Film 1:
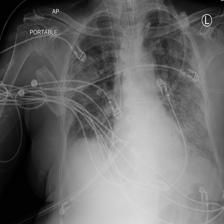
Frontal chest radiograph.
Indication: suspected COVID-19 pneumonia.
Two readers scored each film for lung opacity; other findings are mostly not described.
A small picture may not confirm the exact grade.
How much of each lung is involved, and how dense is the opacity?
Right lung: one reader saw mixed opacity, mostly consolidation, involving over 75%; the other saw mixed opacity, mostly ground-glass, involving 51–75%. Left lung: one reader saw mixed opacity, mostly consolidation, involving over 75%; the other saw mixed opacity, mostly ground-glass, involving over 75%.
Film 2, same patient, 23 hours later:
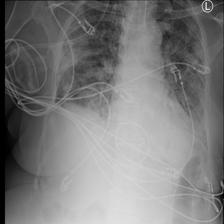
Right lung: one reader saw mixed opacity, mostly consolidation, involving over 75%; the other saw mixed opacity, mostly ground-glass, involving 51–75%. Left lung: one reader saw mixed opacity, mostly consolidation, involving over 75%; the other saw mixed opacity, mostly ground-glass, involving over 75%.
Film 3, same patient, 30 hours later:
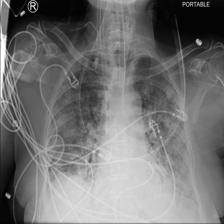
Right lung: one reader saw mixed opacity, mostly consolidation, involving over 75%; the other saw mixed opacity, mostly ground-glass, involving over 75%. Left lung: one reader saw mixed opacity, mostly consolidation, involving over 75%; the other saw mixed opacity, mostly ground-glass, involving over 75%.
From the first film to the last, mean total extent rose from 7.5 to 8 of 8.